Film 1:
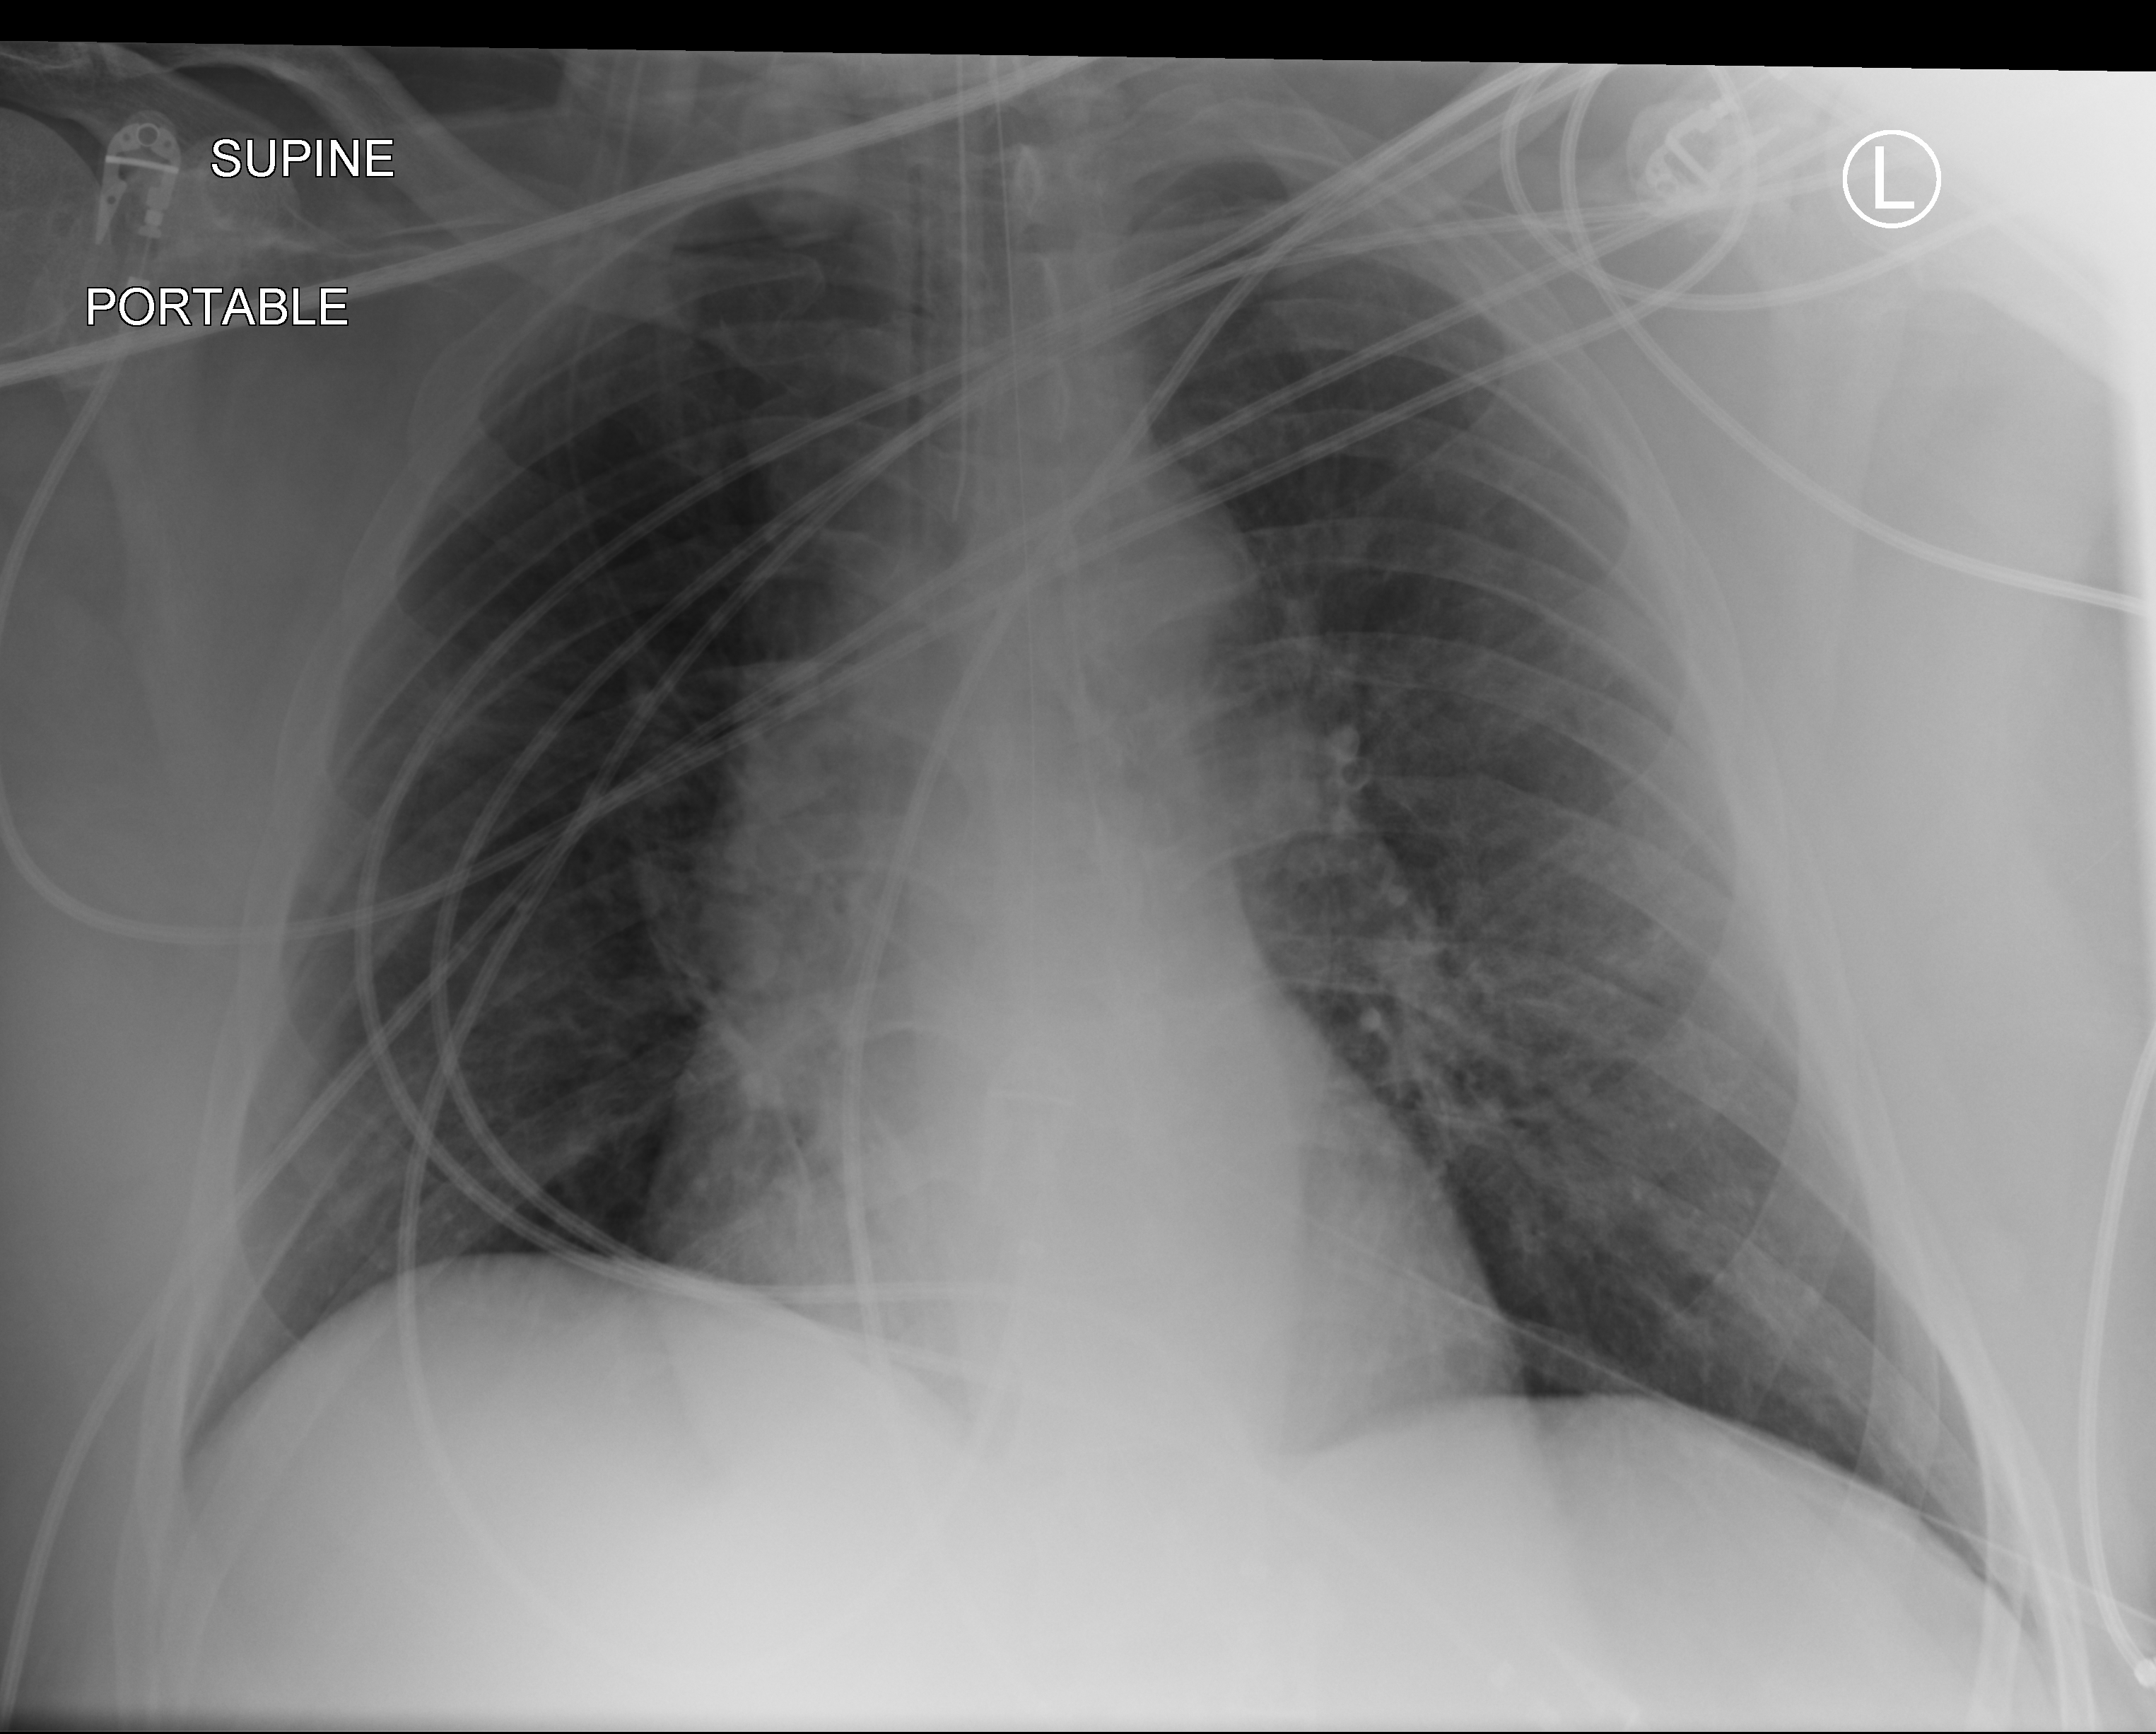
Frontal chest radiograph.
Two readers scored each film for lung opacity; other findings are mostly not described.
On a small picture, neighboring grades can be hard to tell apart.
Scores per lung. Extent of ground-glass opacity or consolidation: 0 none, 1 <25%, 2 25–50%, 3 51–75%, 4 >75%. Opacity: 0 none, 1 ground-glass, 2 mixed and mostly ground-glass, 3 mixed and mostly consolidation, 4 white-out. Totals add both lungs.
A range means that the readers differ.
Right lung extent 1, opacity 1; left lung extent 2, opacity 1. Mean totals: extent 3 of 8, opacity 2 of 8.
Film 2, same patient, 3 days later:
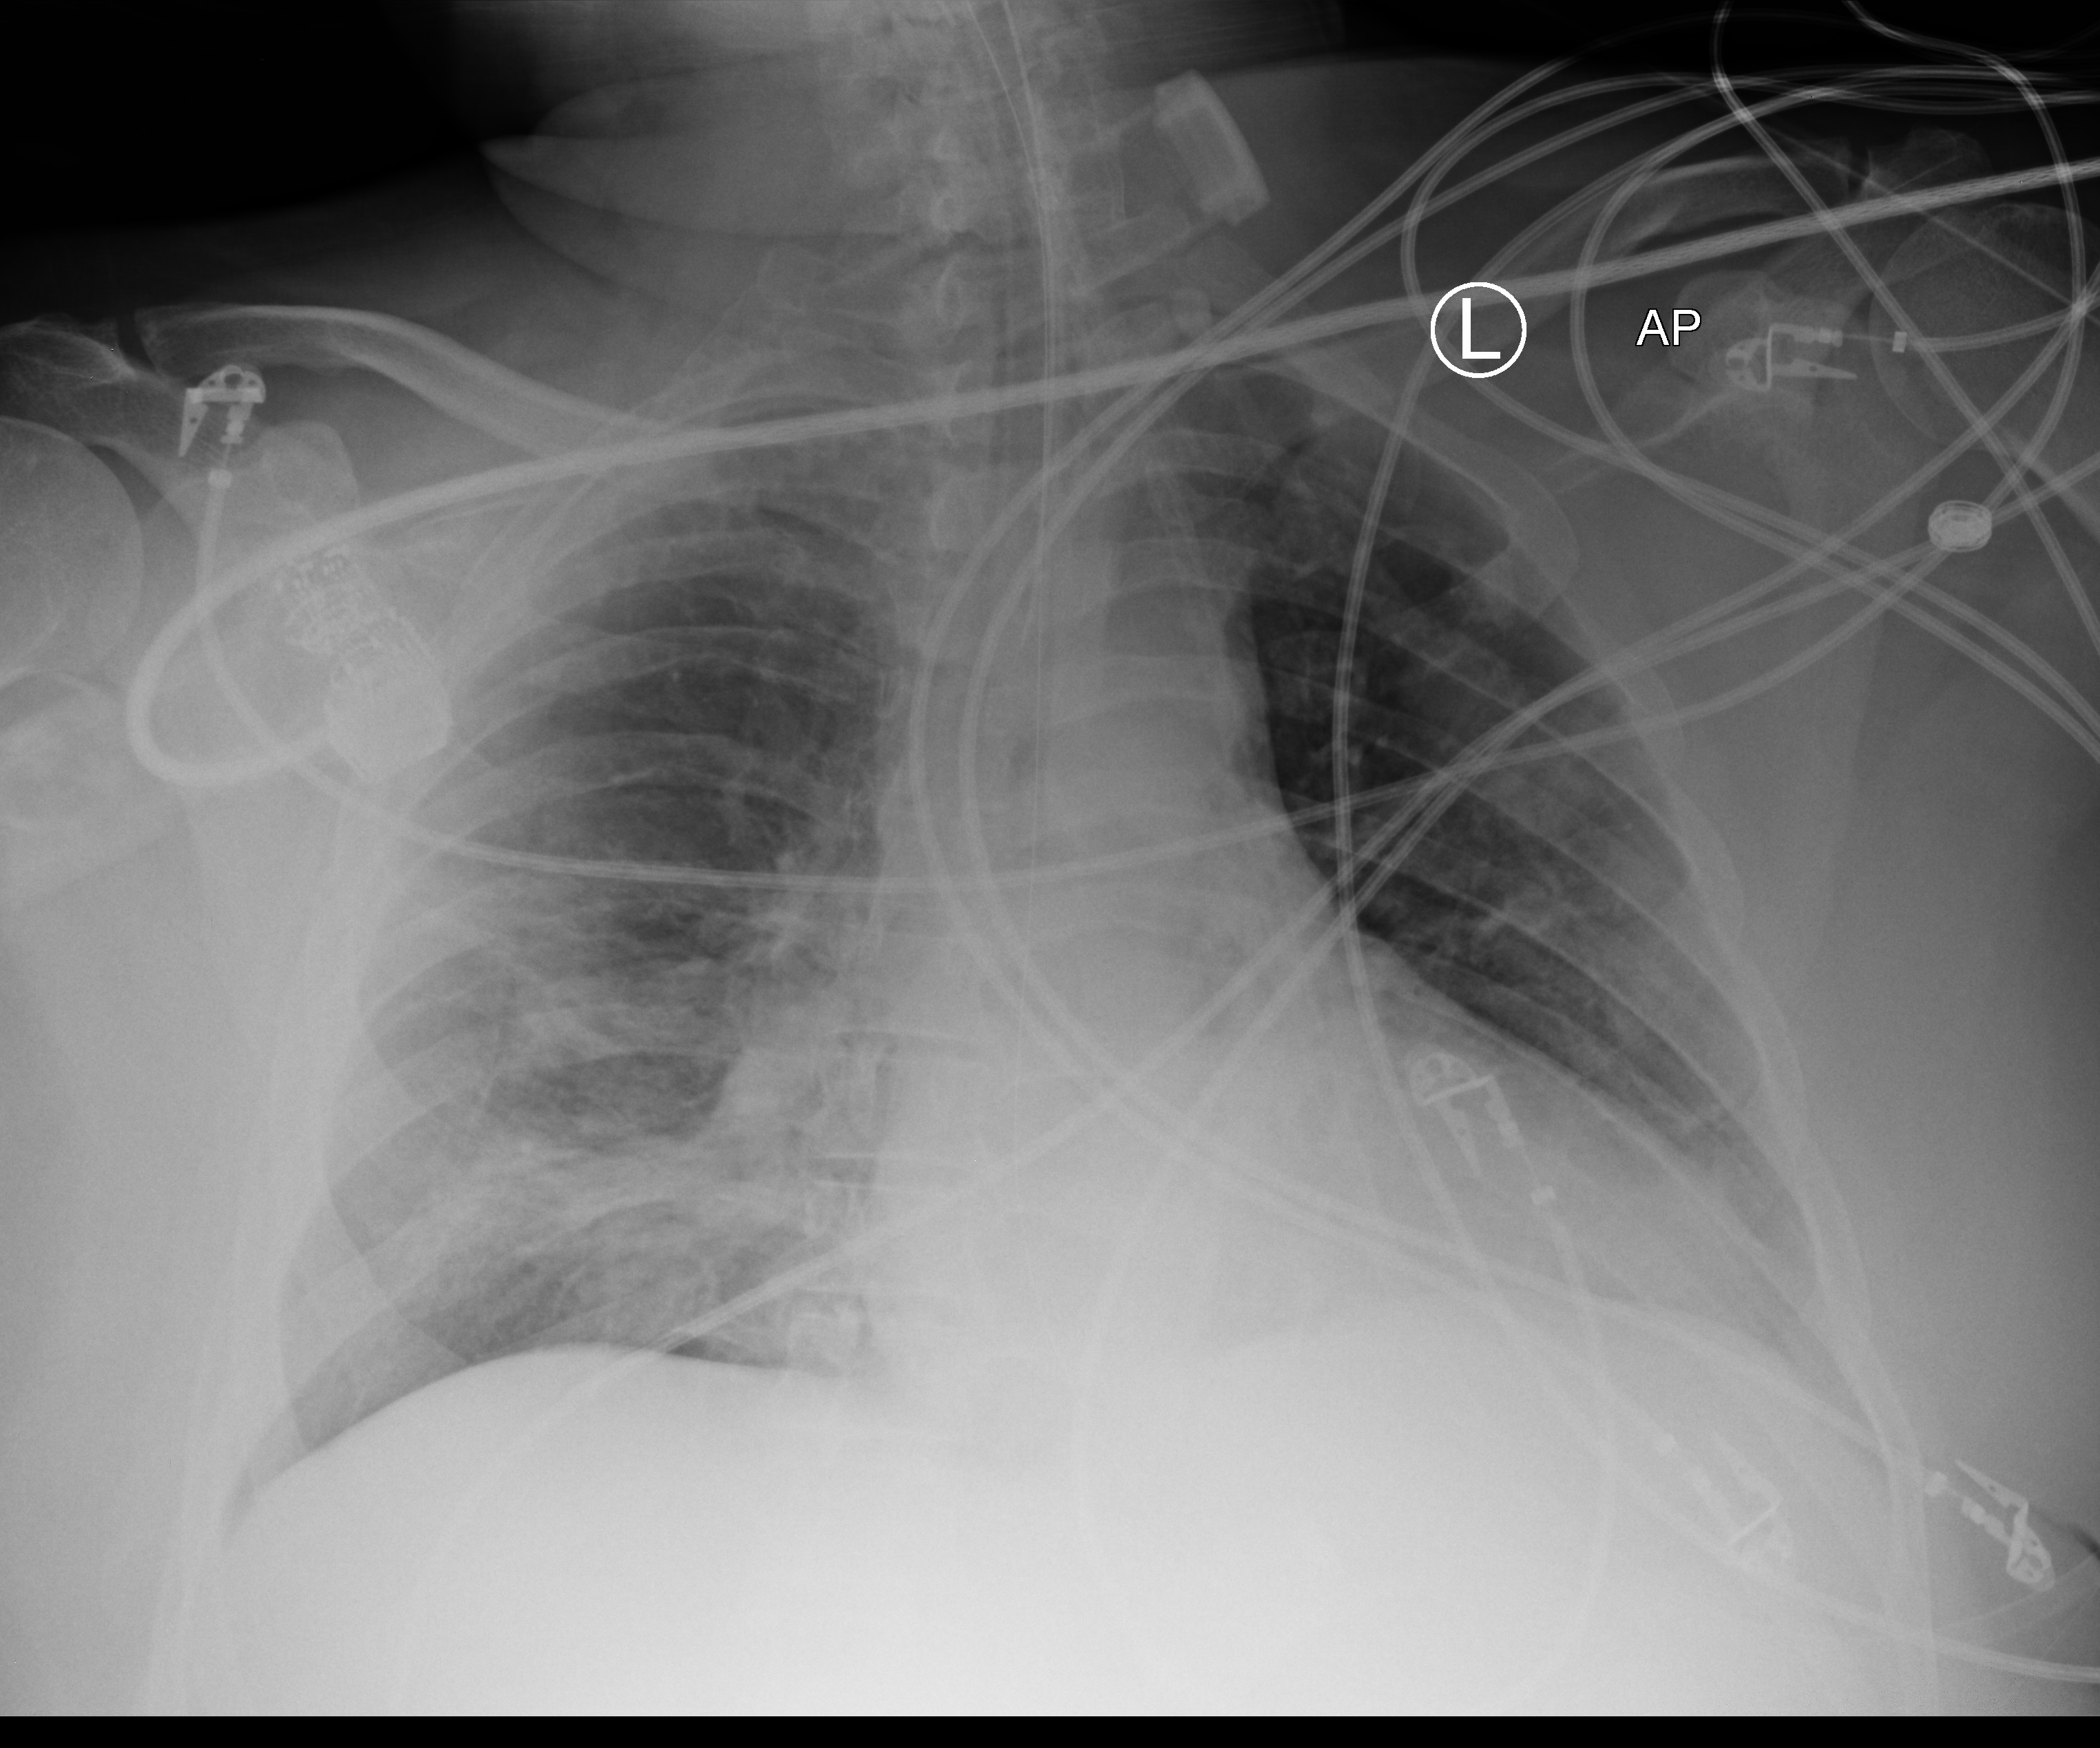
Right lung extent 2–3, opacity 2; left lung extent 2, opacity 1–2. Mean totals: extent 4.5 of 8, opacity 3.5 of 8.
Mean total extent rose from 3 of 8 on the first film to 4.5 on the last.